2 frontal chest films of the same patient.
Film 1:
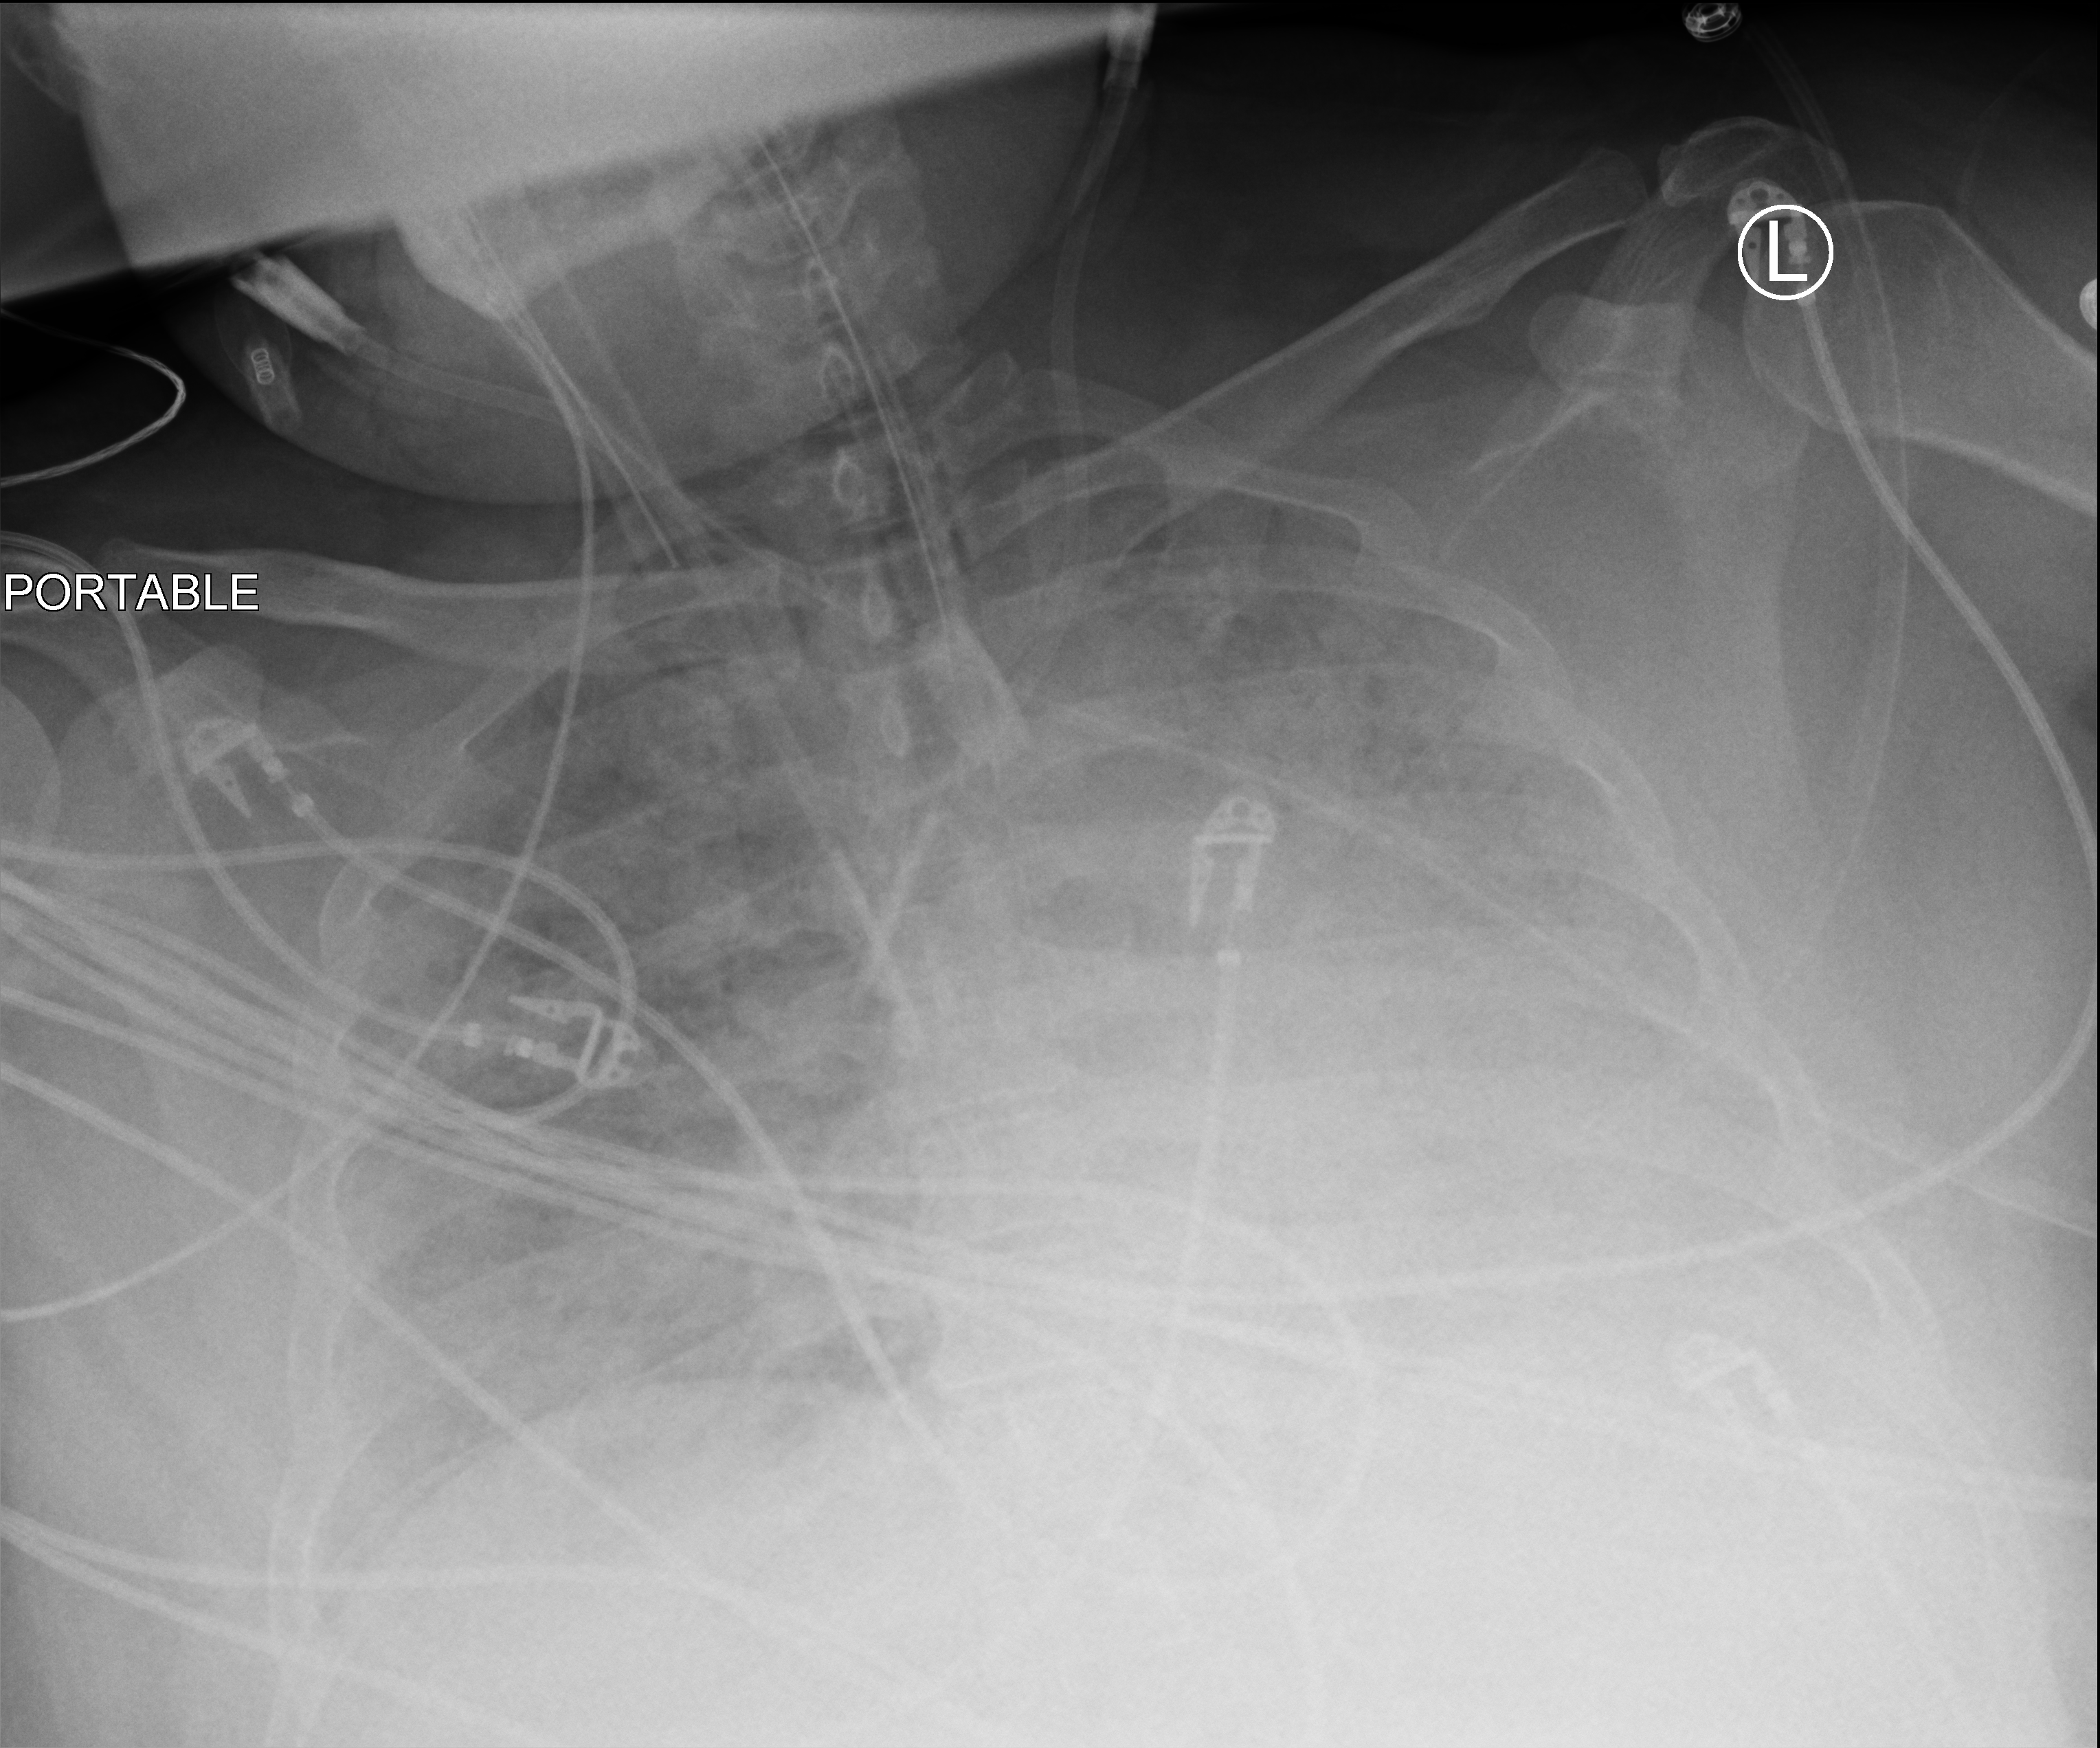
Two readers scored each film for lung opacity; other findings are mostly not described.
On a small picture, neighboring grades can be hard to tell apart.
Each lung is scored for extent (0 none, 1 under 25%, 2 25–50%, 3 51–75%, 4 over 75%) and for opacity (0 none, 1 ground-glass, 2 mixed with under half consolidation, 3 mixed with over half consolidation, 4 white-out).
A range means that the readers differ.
Right lung extent 4, opacity 3; left lung extent 4, opacity 4. Mean totals: extent 8 of 8, opacity 7 of 8.
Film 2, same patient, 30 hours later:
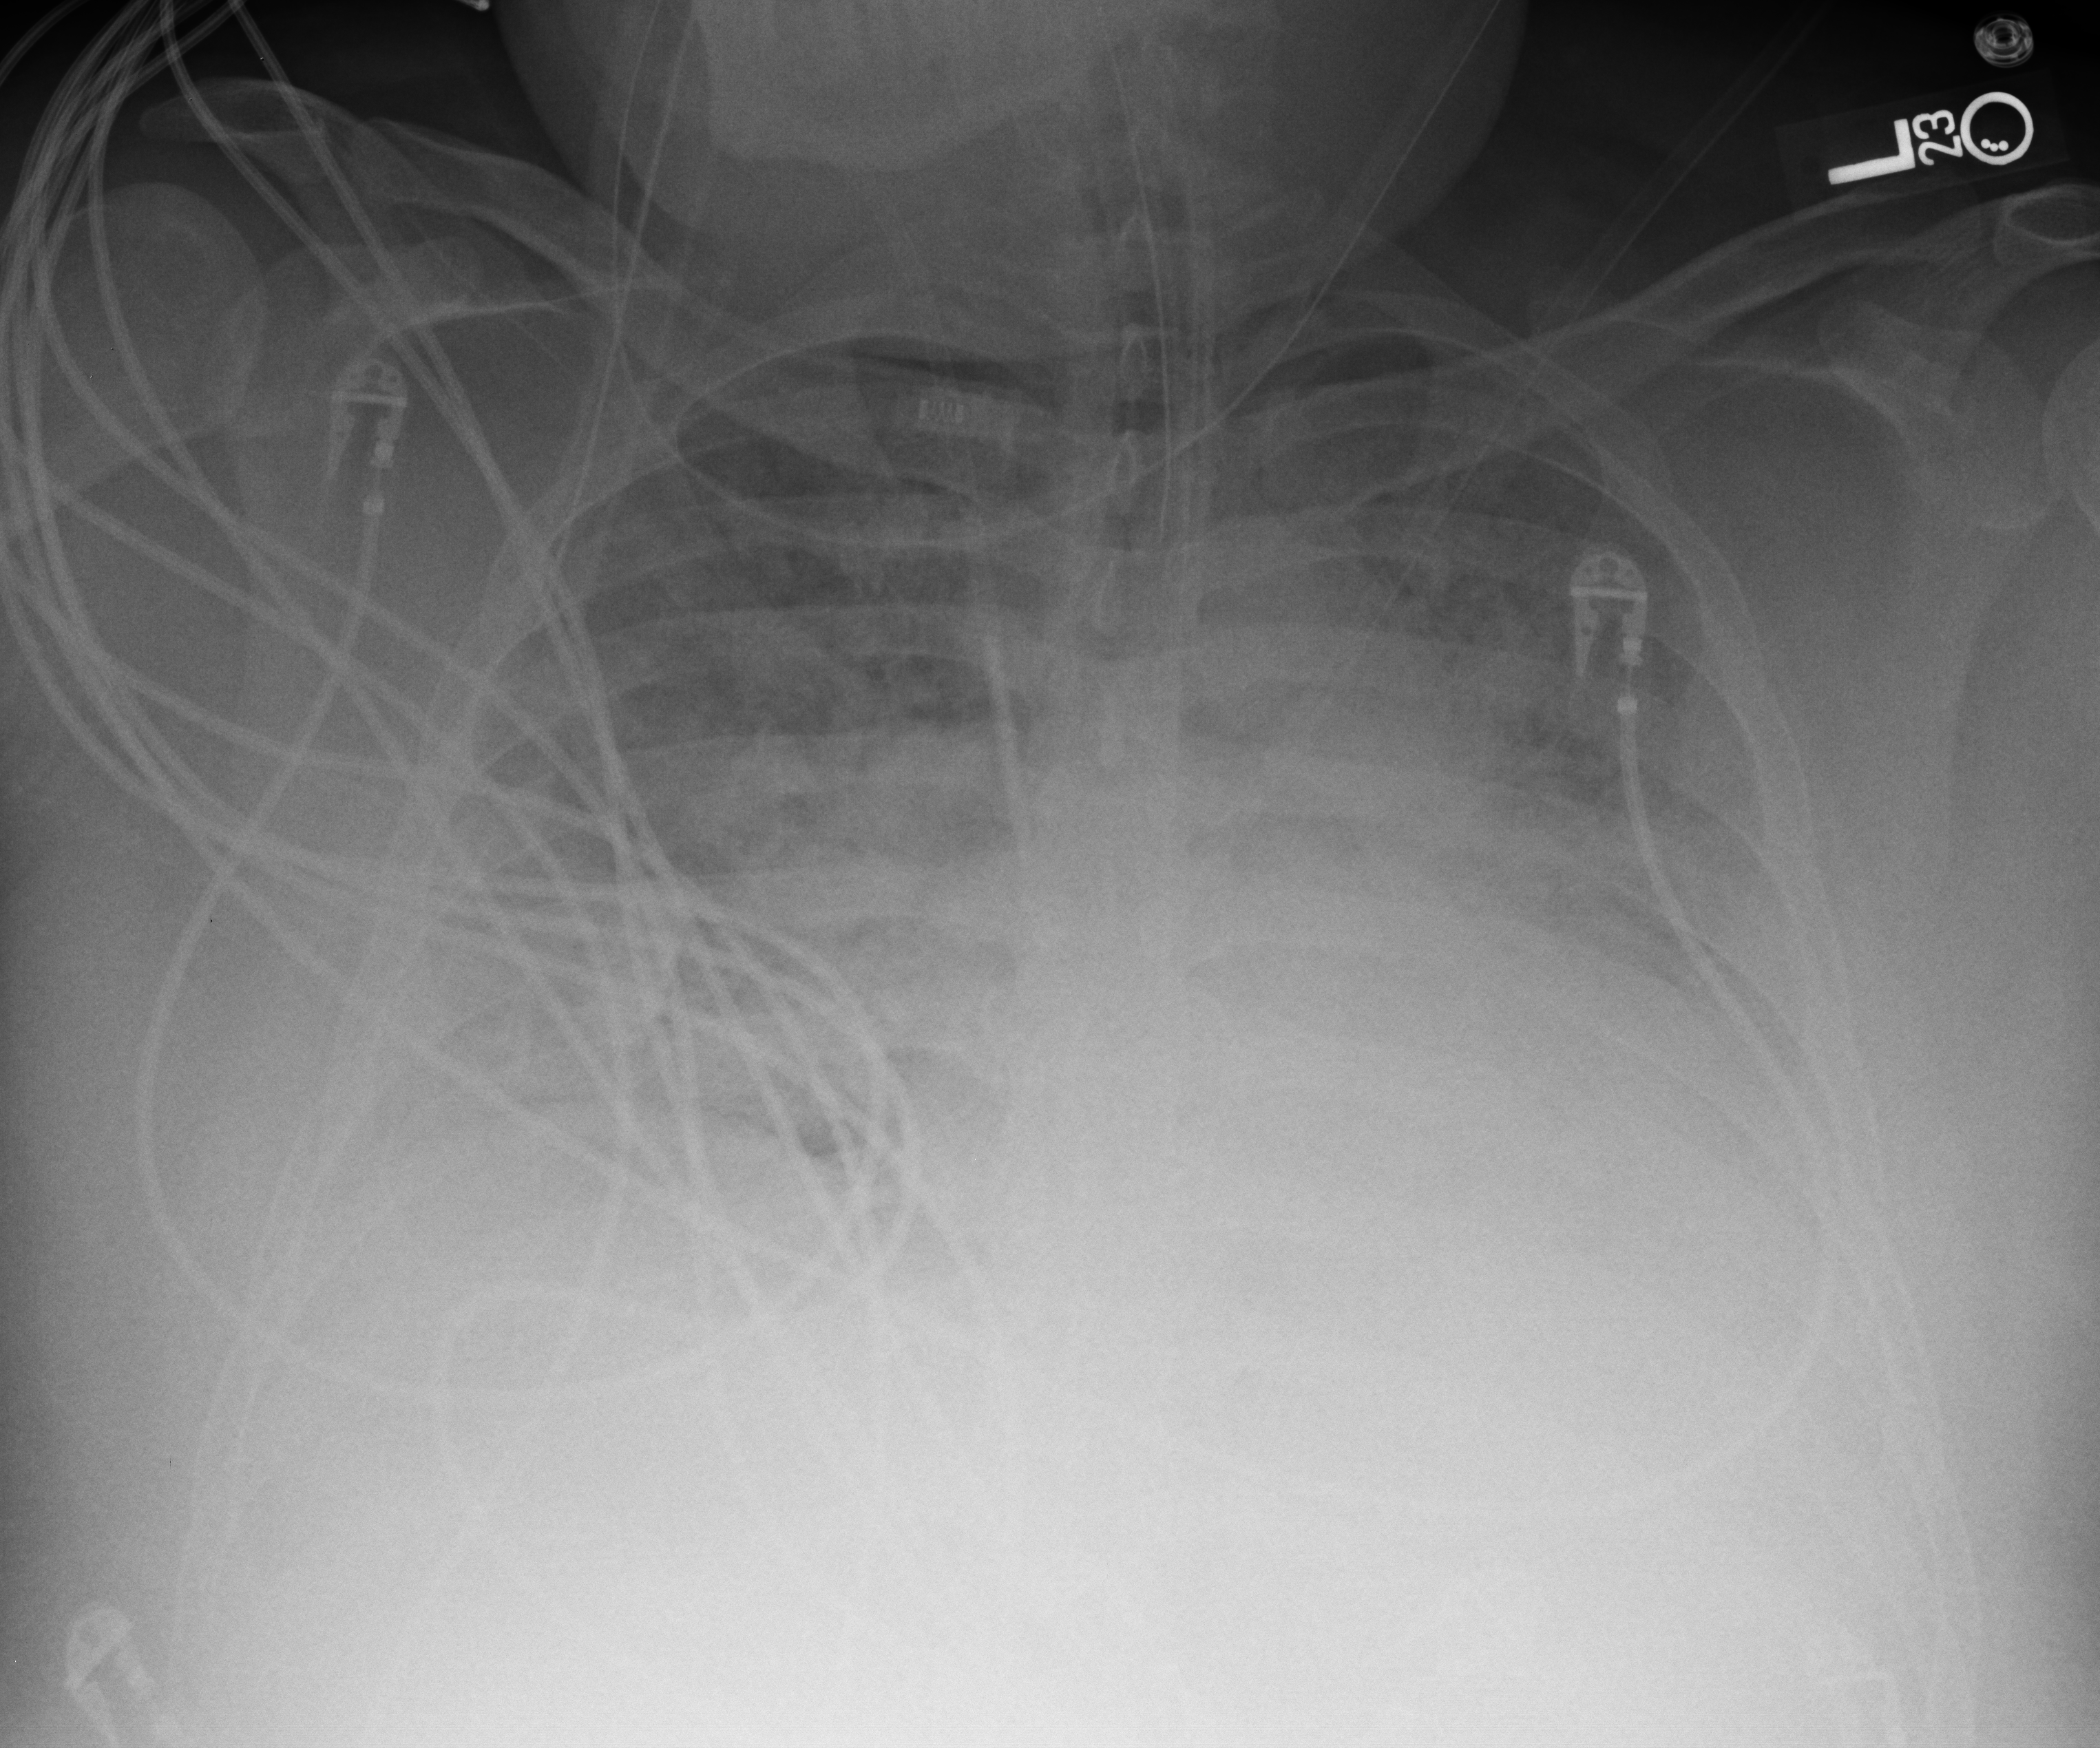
Right lung extent 4, opacity 3; left lung extent 4, opacity 3. Mean totals: extent 8 of 8, opacity 6 of 8.
Mean total extent is 8 of 8 on both the first and the last film.